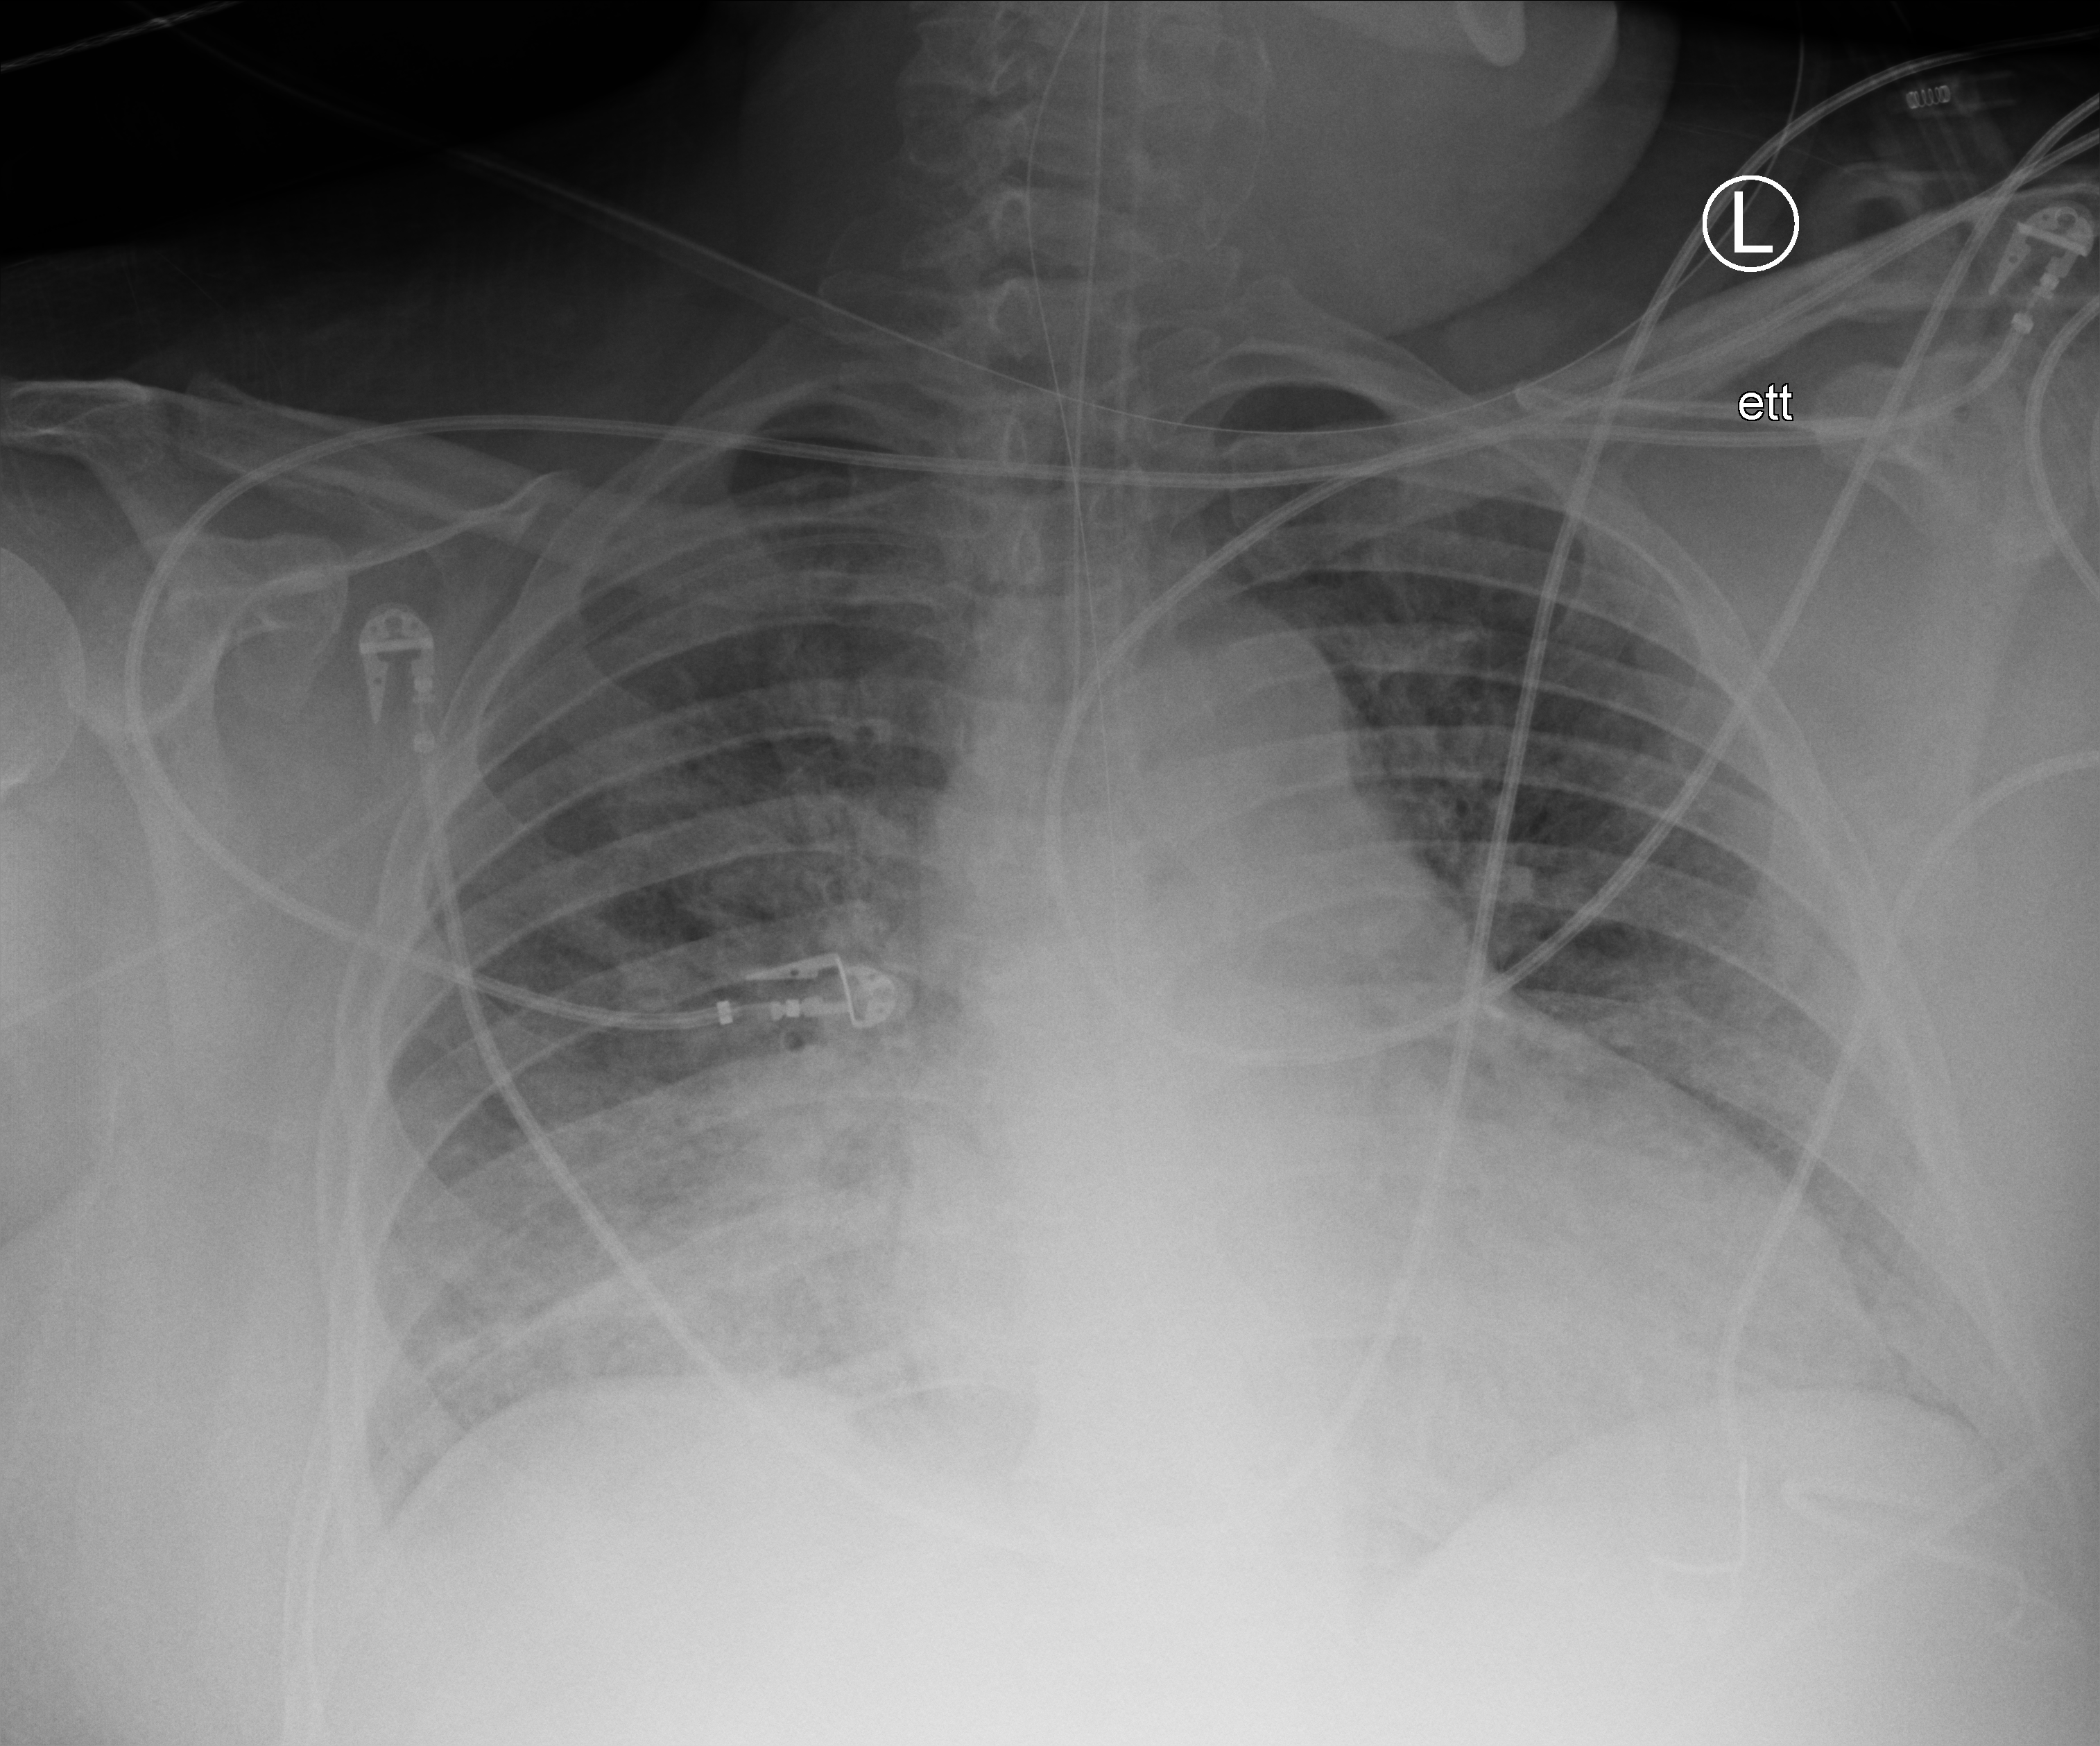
Chest X-ray, frontal view.
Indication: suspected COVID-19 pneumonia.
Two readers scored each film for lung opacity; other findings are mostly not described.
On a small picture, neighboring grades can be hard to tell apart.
Right lung: mixed opacity, mostly consolidation, involving 51–100% (readers differ). Left lung: one reader saw mixed opacity, mostly ground-glass, involving 51–75%; the other saw ground-glass opacity, involving 25–50%.